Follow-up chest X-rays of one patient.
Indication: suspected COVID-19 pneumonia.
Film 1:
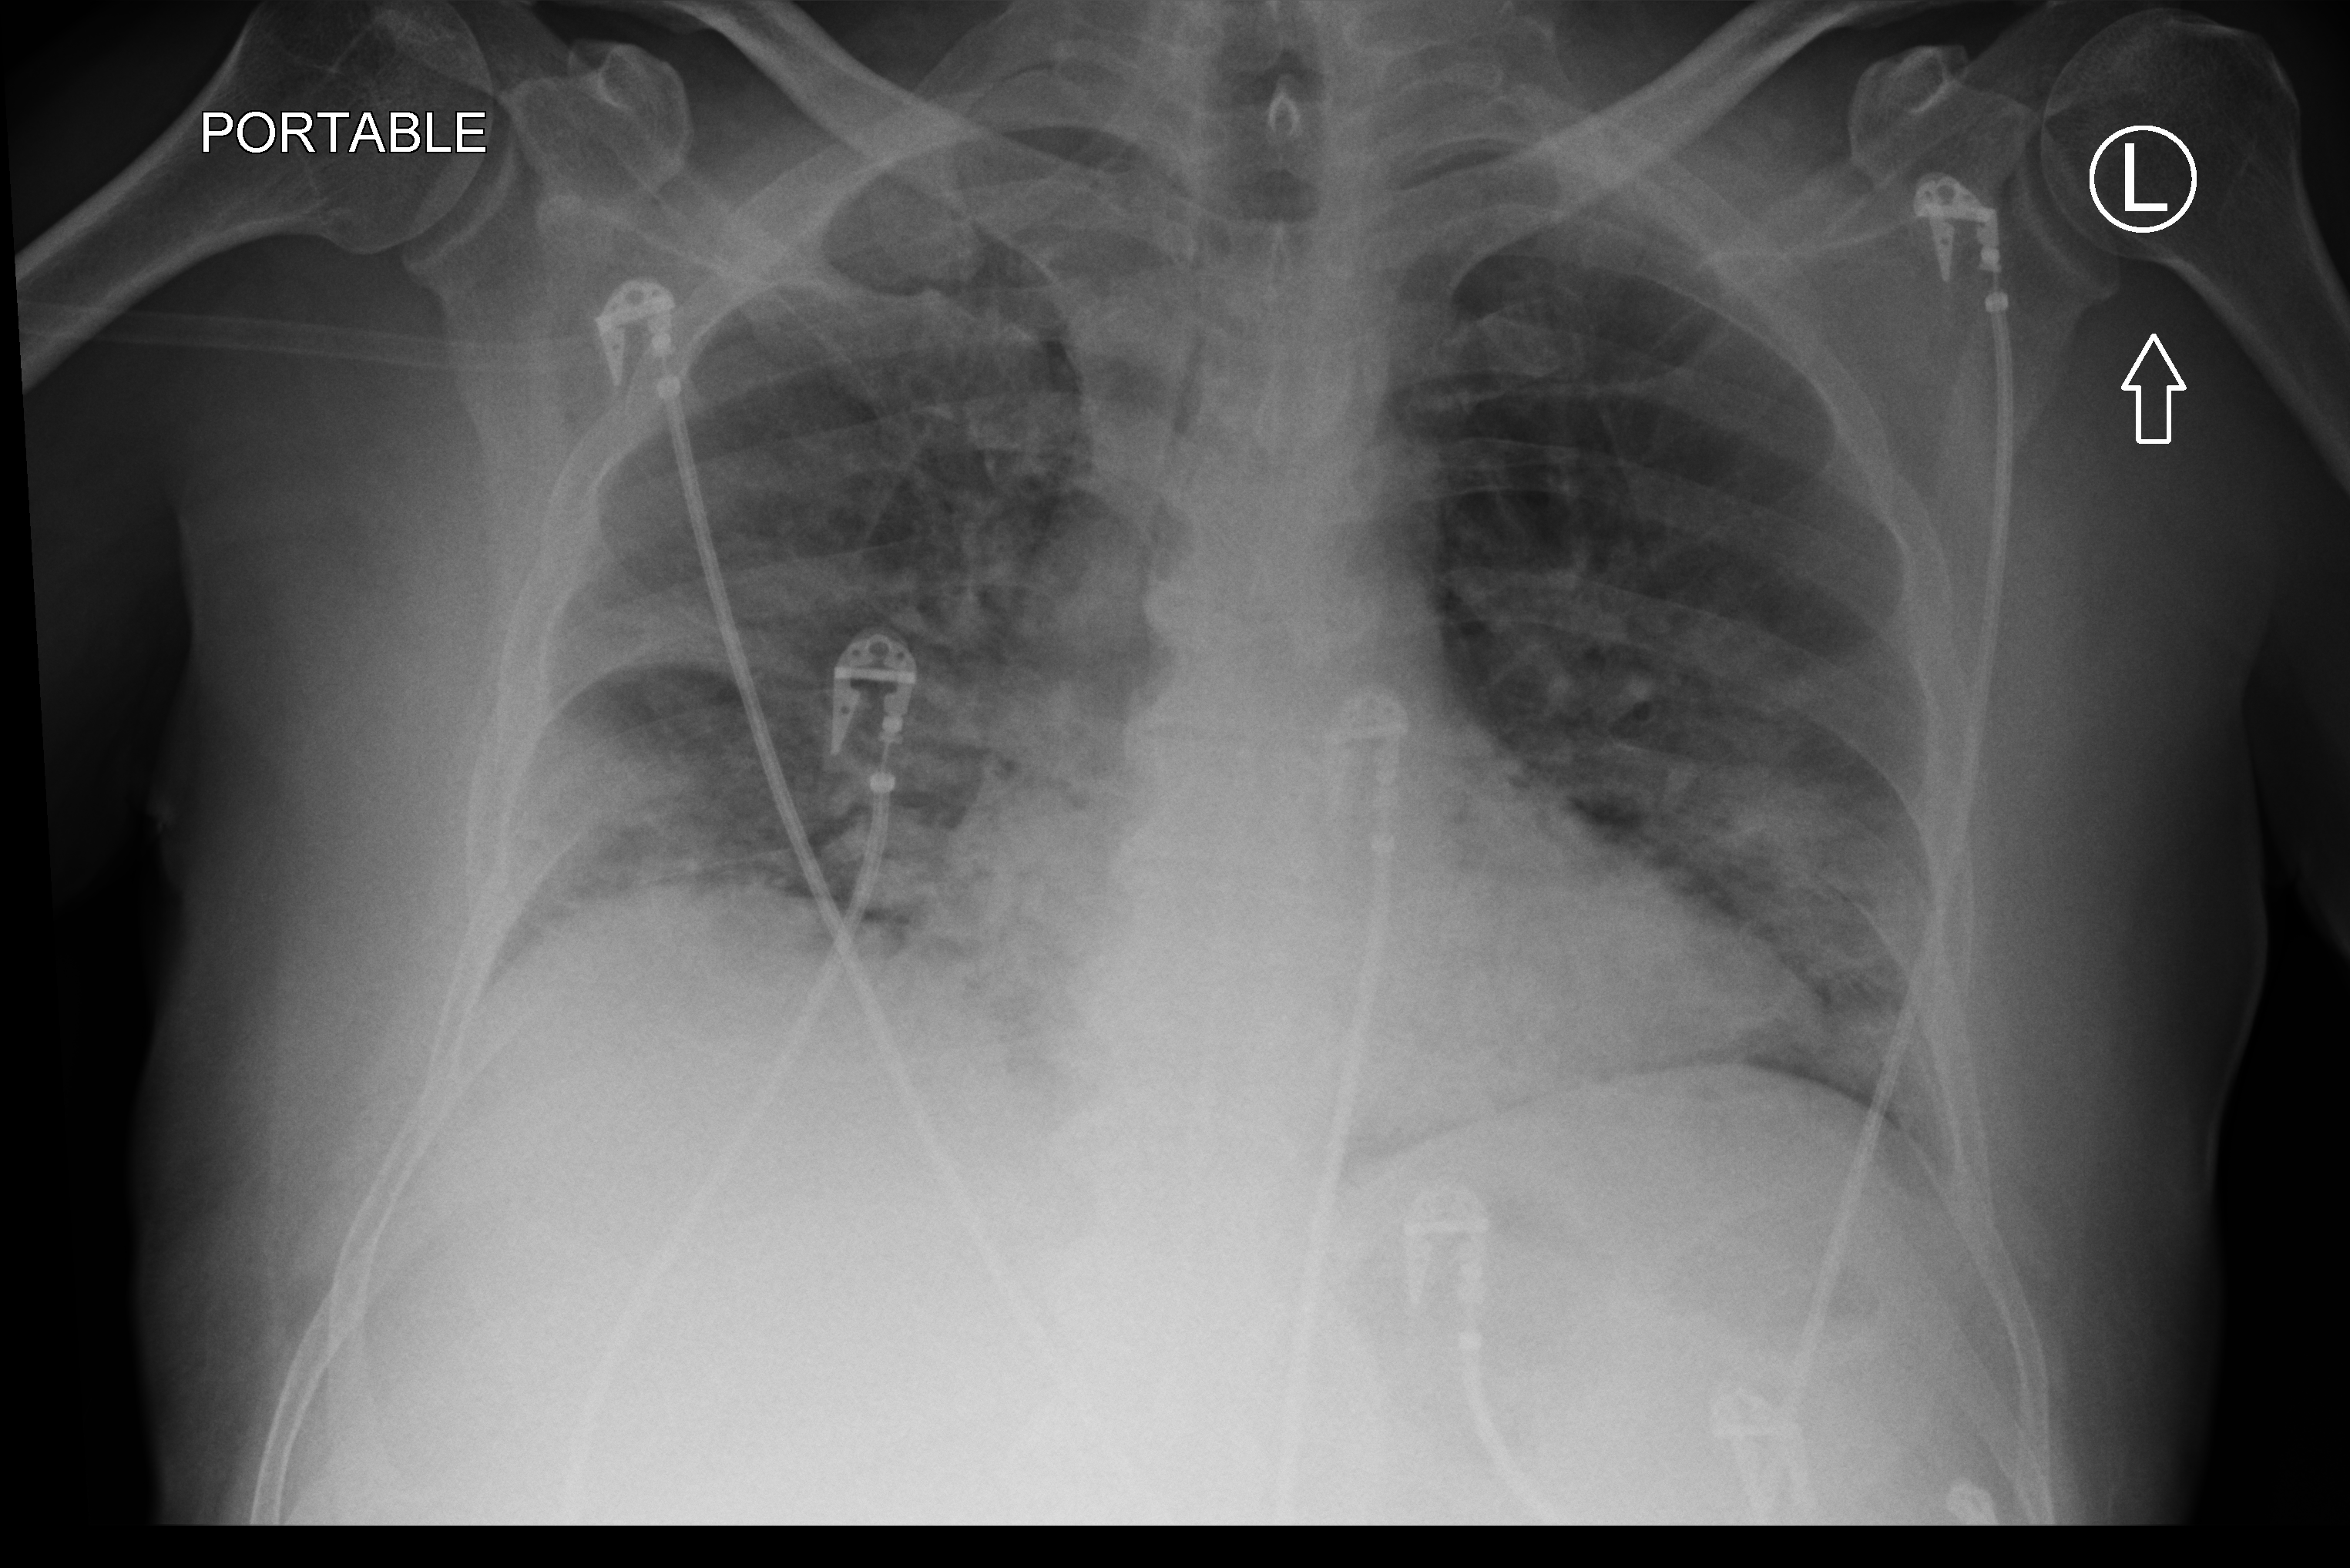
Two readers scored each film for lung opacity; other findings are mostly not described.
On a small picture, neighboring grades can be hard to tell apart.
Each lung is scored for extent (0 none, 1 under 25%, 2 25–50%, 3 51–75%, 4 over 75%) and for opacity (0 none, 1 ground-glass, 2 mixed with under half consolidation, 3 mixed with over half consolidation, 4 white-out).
Reader 1: extent right 2, left 2 (total 4); opacity right 2, left 2 (total 4).
Reader 2: extent right 2, left 3 (total 5); opacity right 2, left 2 (total 4).
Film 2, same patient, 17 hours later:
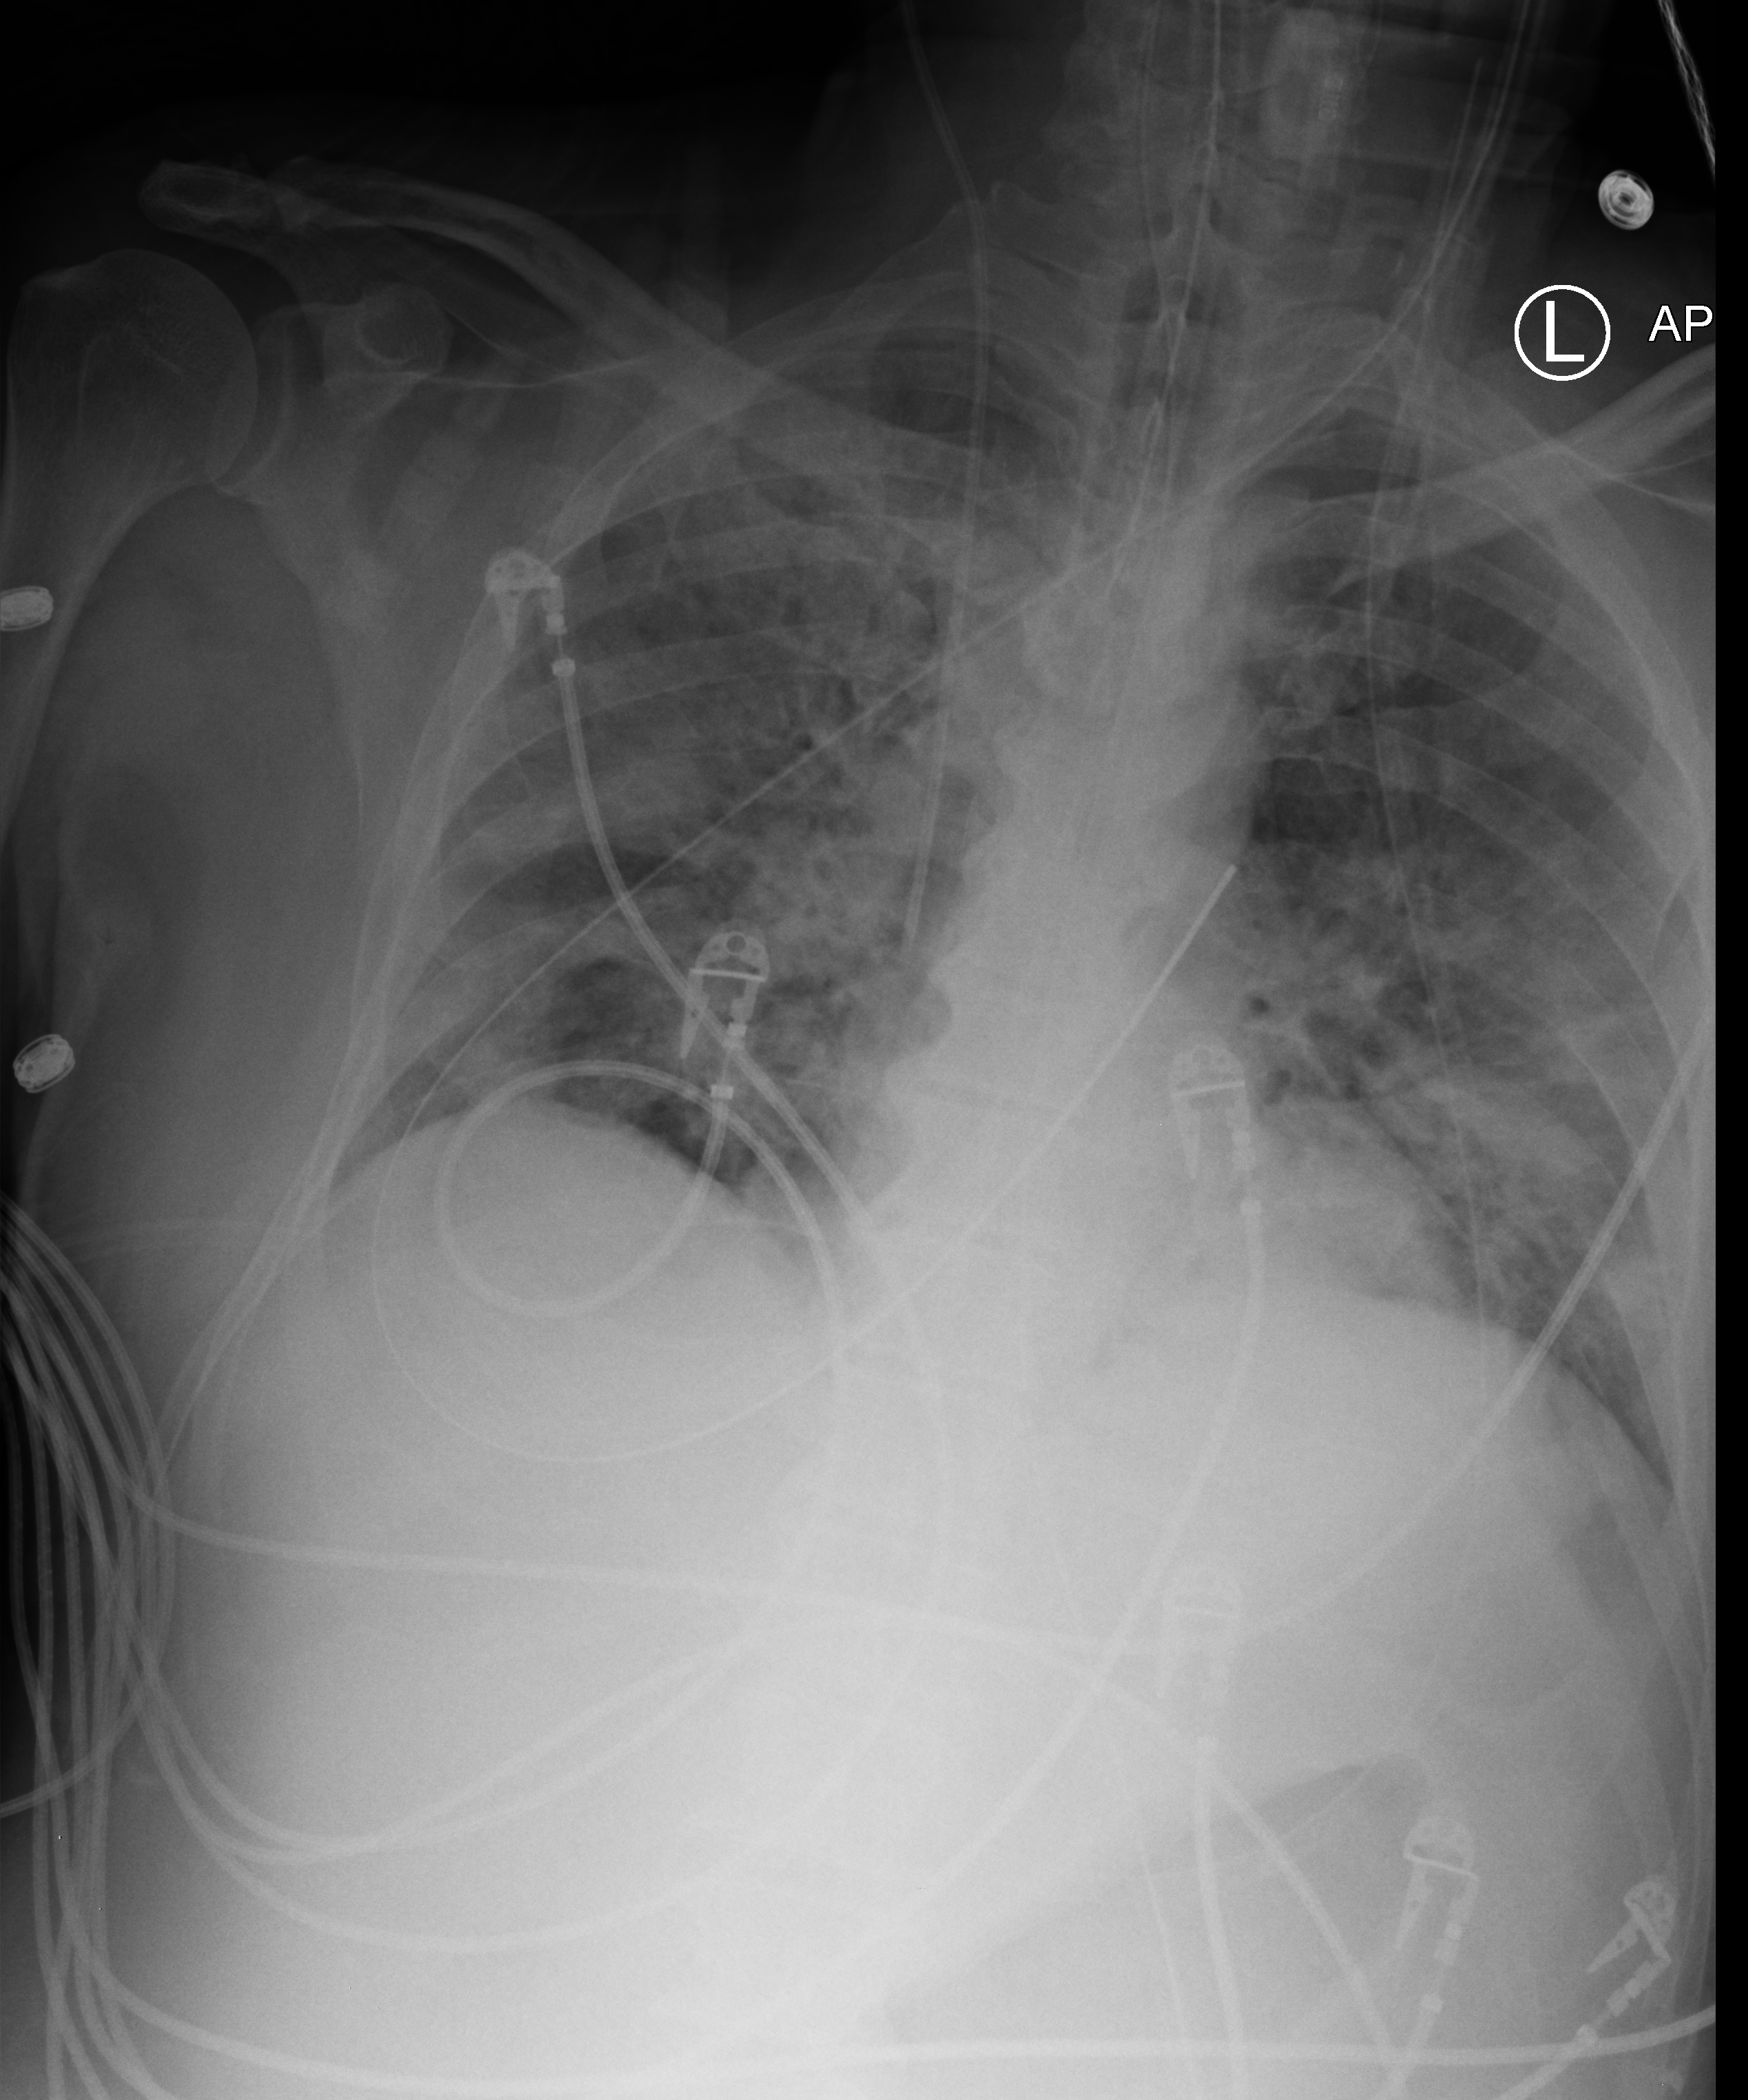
Reader 1: extent right 4, left 3 (total 7); opacity right 3, left 2 (total 5).
Reader 2: extent right 4, left 4 (total 8); opacity right 3, left 2 (total 5).
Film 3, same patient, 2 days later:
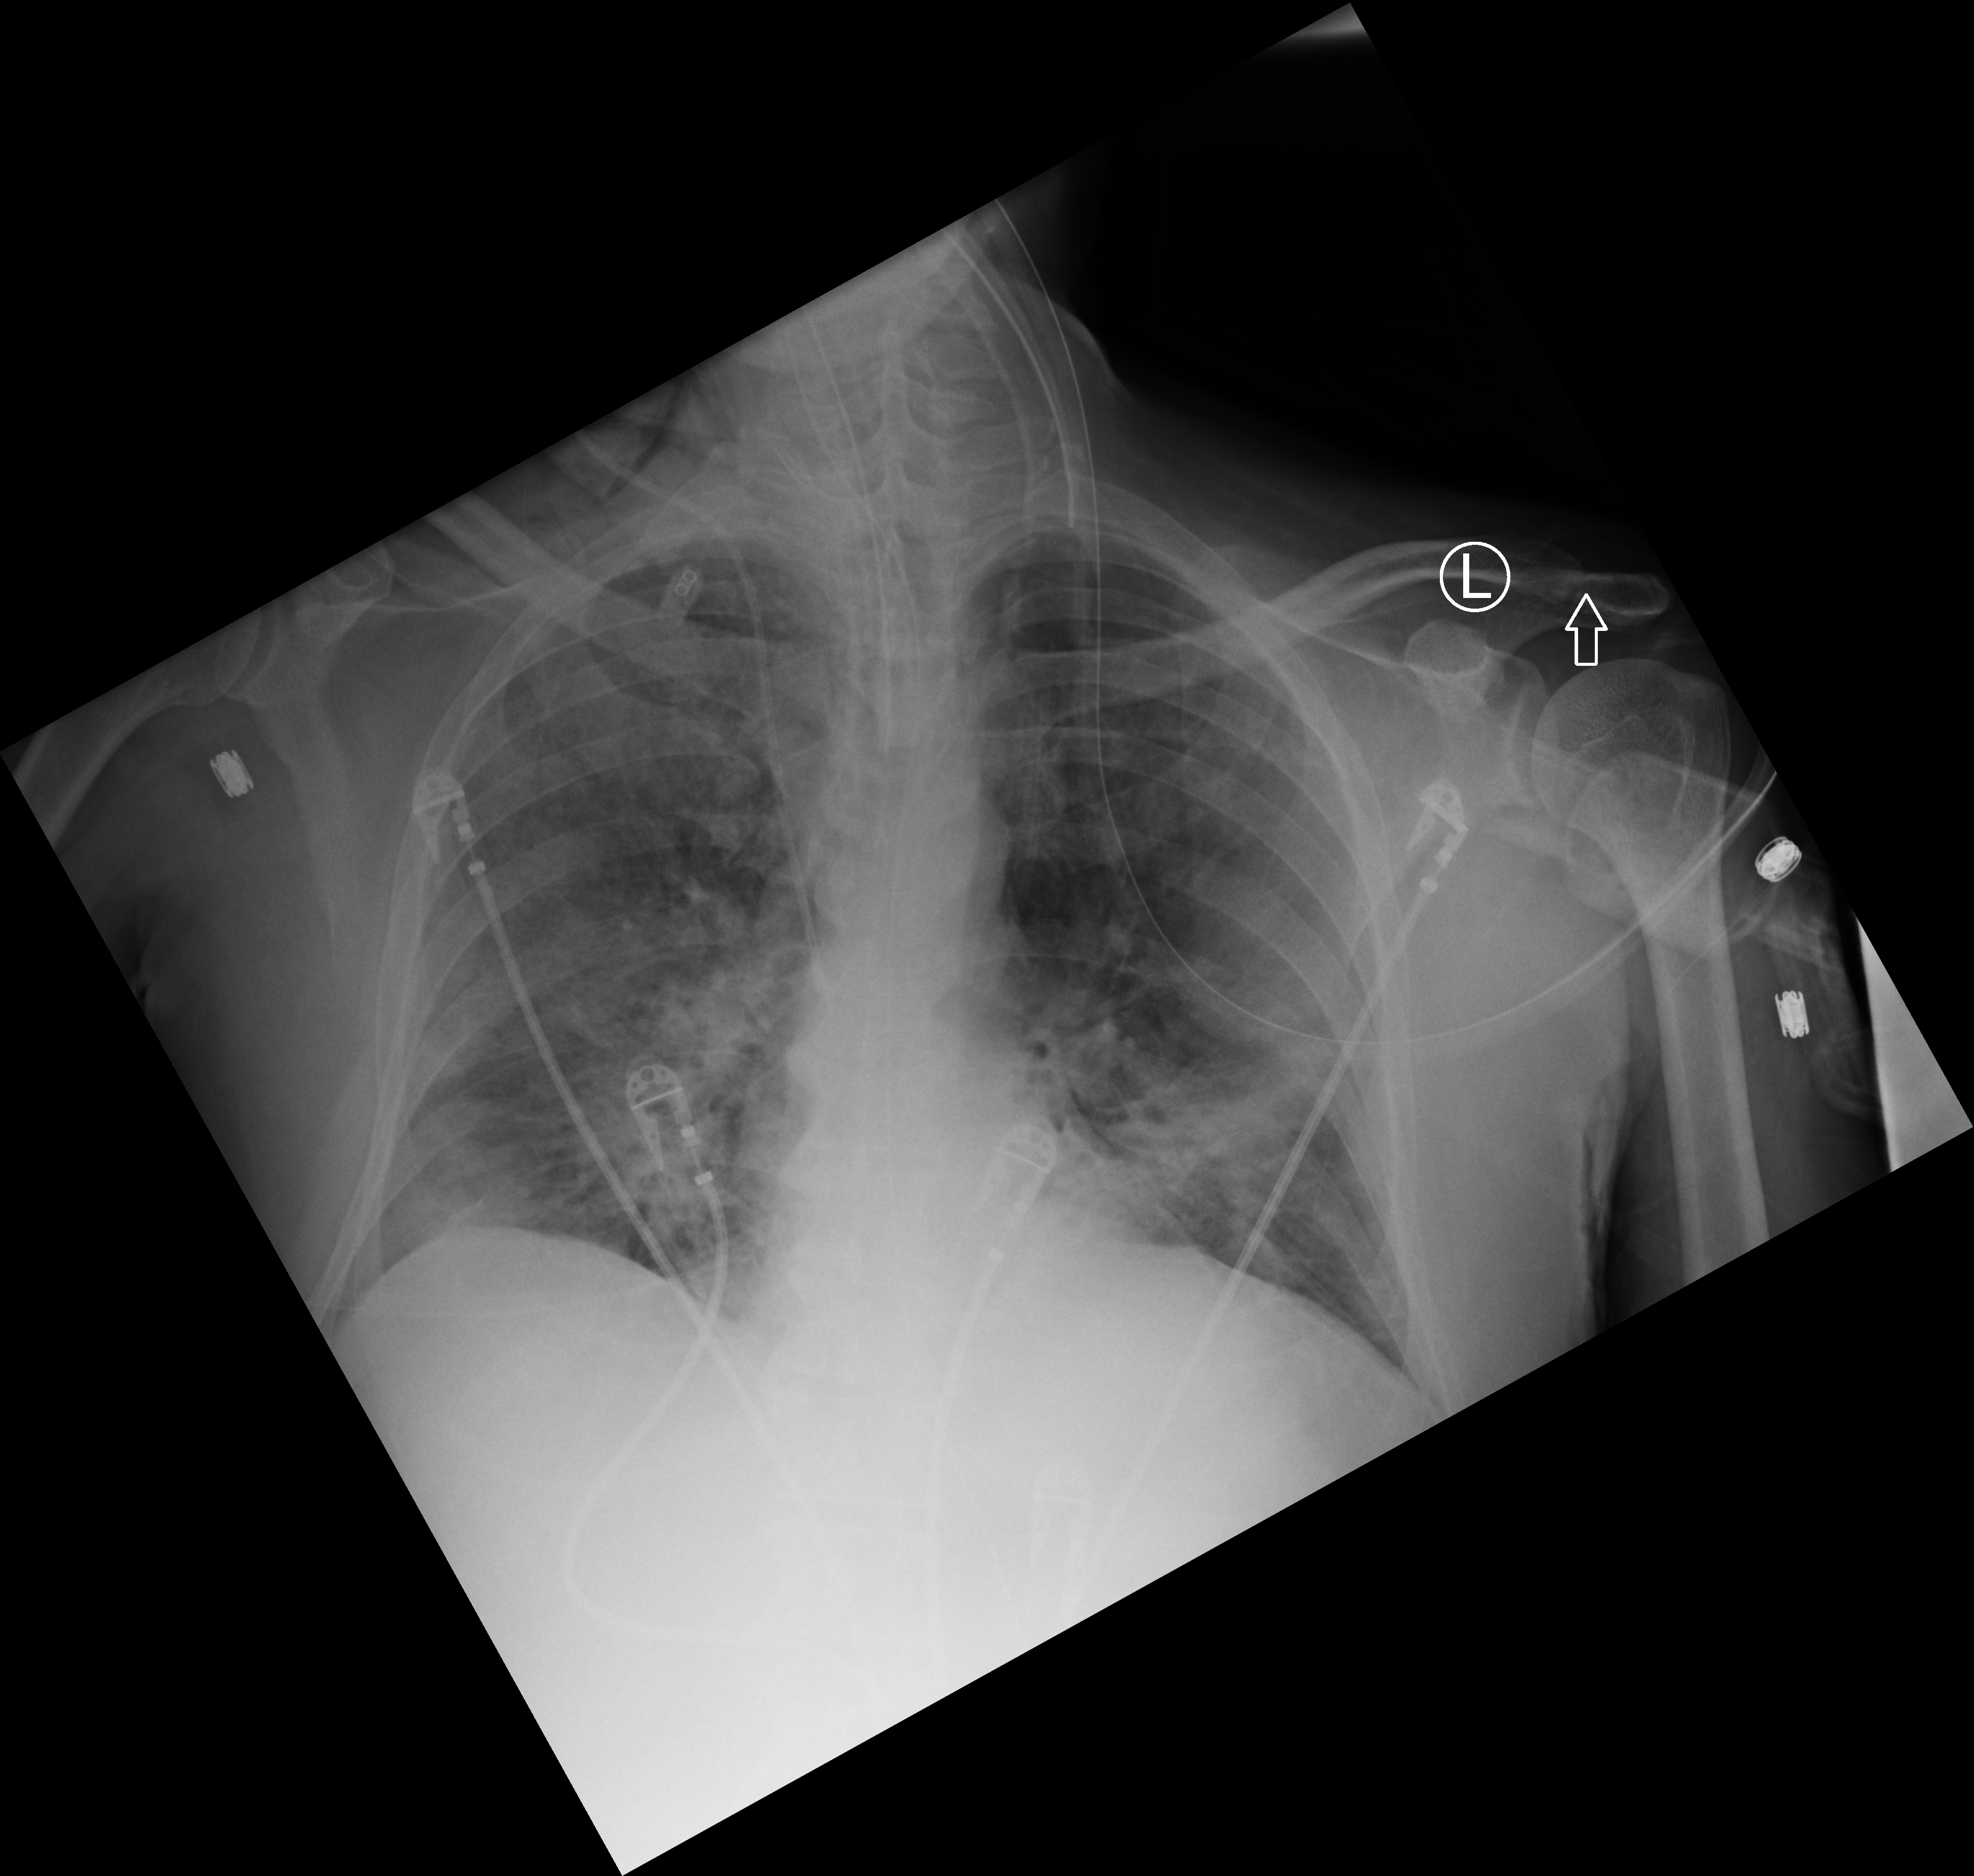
Reader 1: extent right 4, left 3 (total 7); opacity right 2, left 2 (total 4).
Reader 2: extent right 4, left 3 (total 7); opacity right 2, left 2 (total 4).
From the first film to the last, mean total extent rose from 4.5 to 7 of 8.